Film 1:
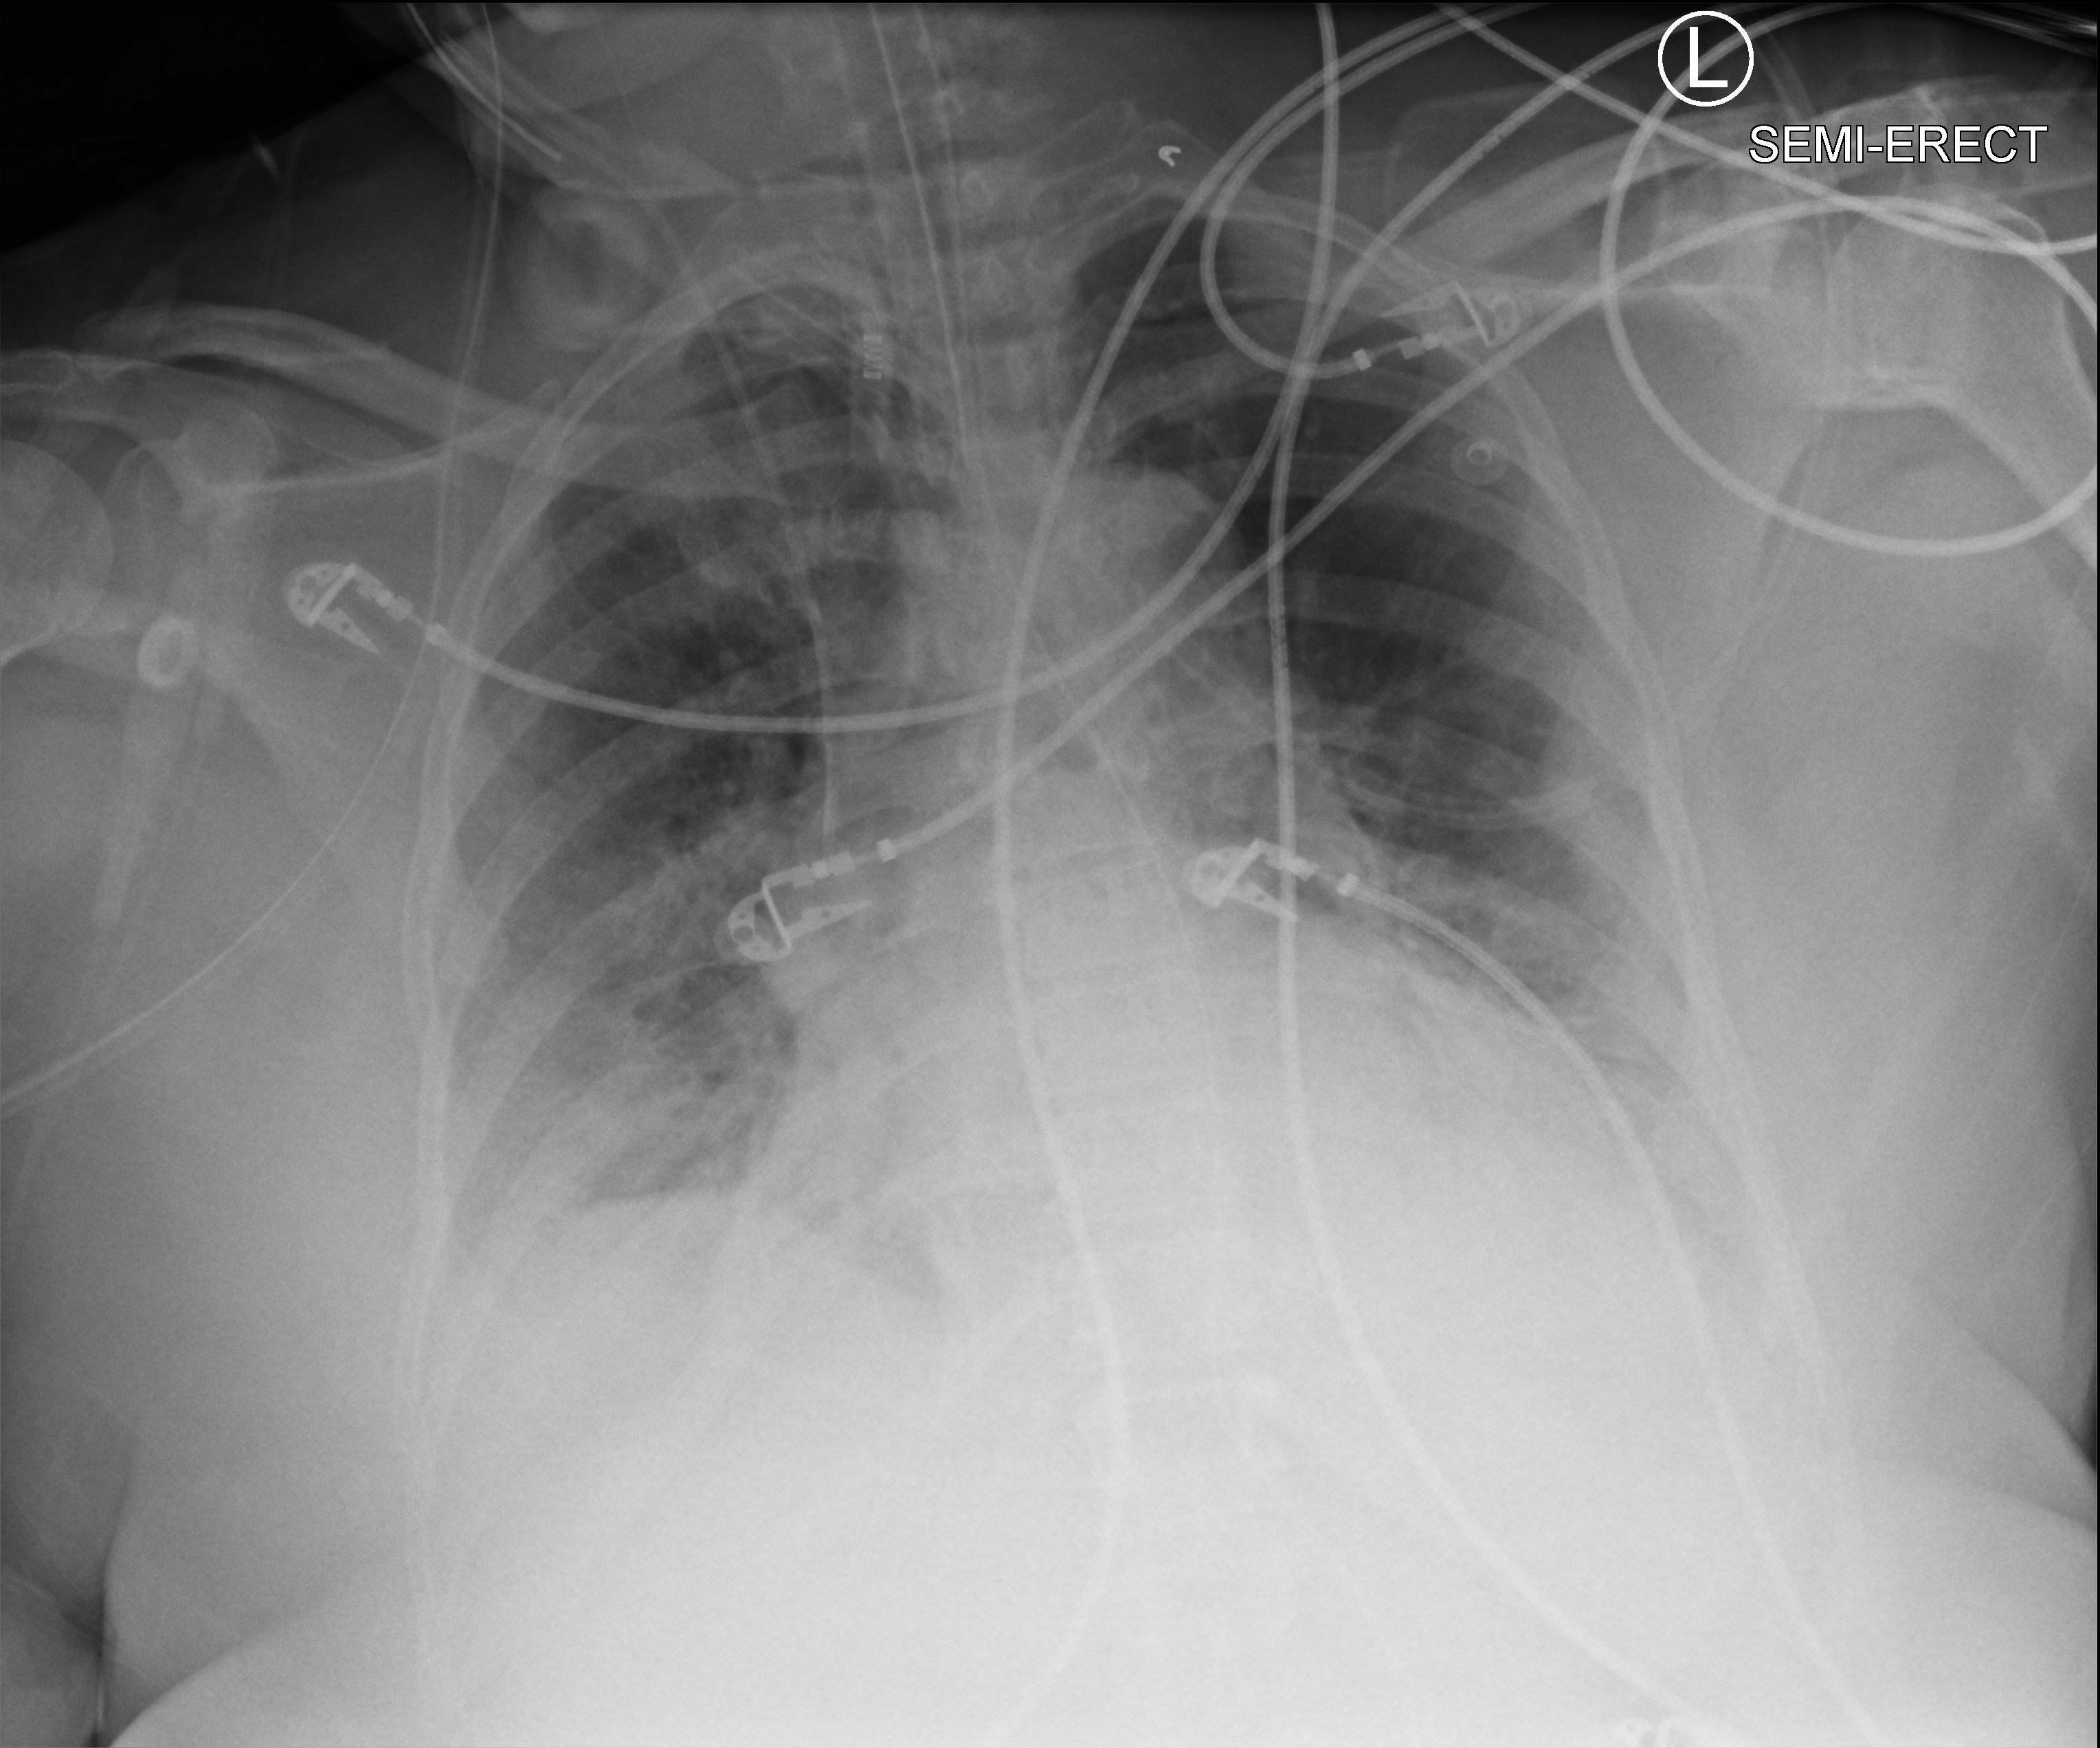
Frontal chest radiograph.
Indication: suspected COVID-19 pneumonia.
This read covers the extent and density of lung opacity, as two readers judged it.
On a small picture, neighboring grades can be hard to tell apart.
Right lung: ground-glass opacity, involving 25–75% (readers differ). Left lung: mixed opacity, mostly ground-glass, involving up to 50% (readers differ).
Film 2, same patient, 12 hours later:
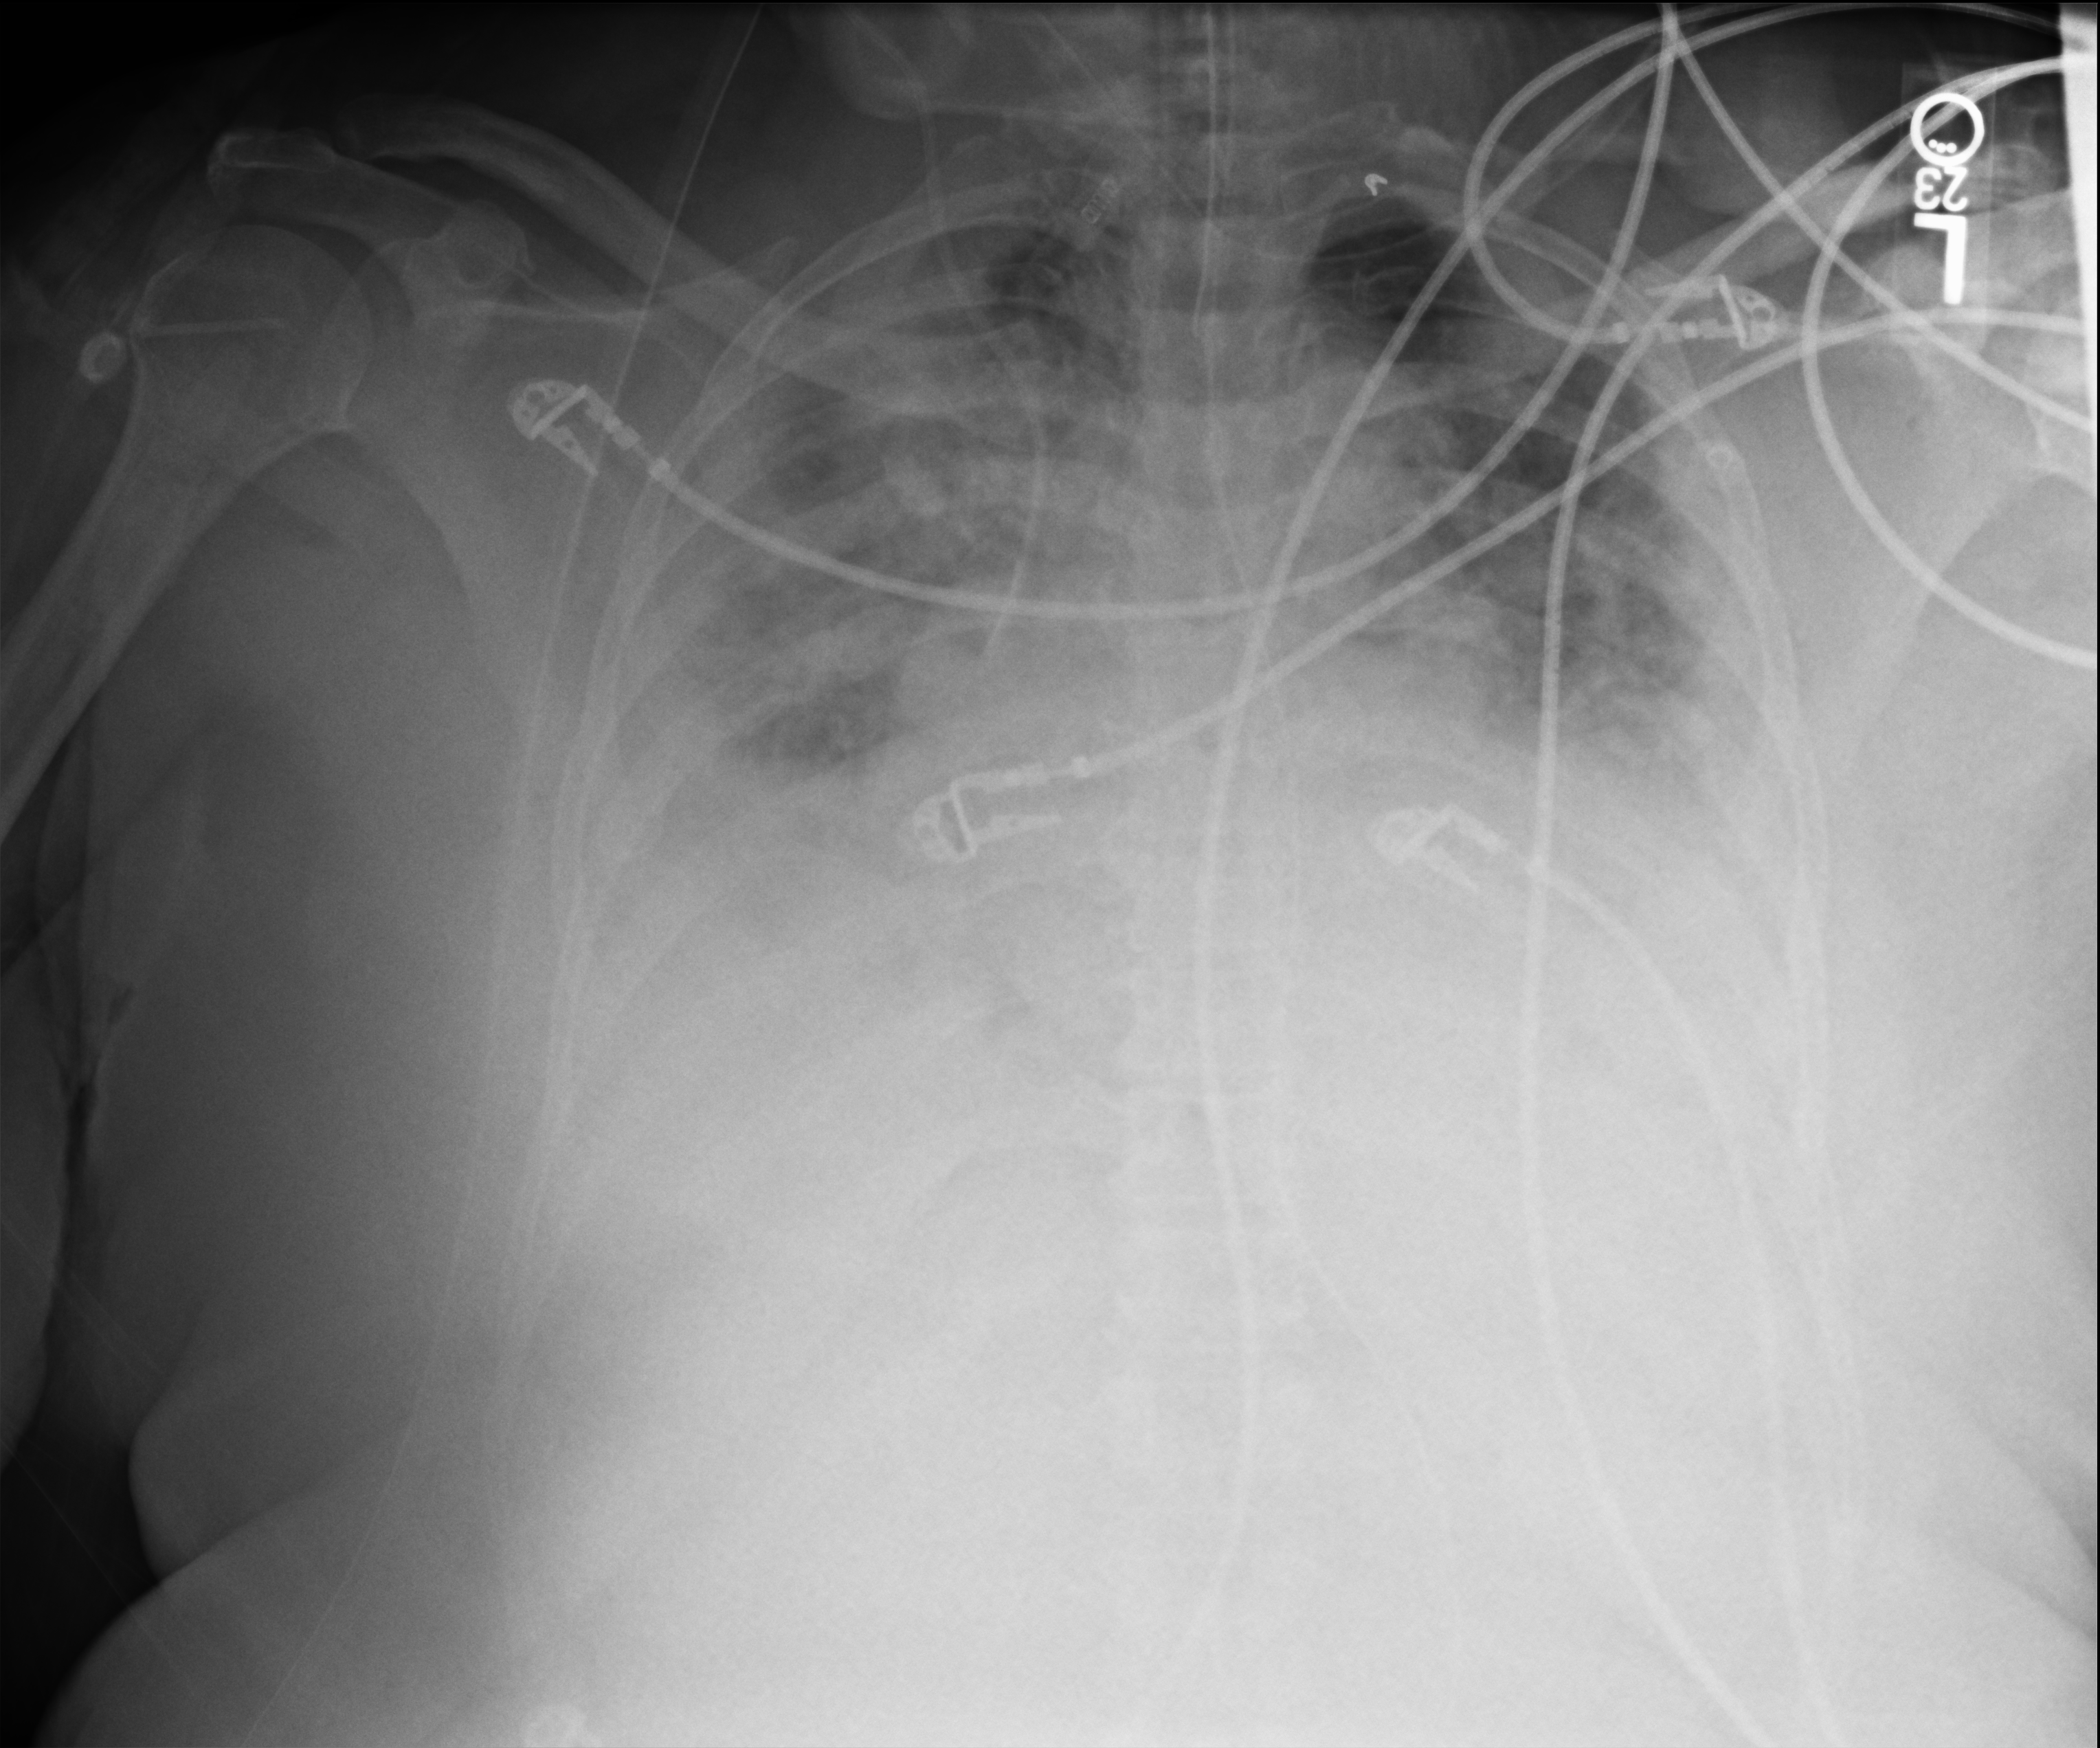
Right lung: mixed opacity, mostly consolidation, involving over 75%. Left lung: mixed opacity, mostly consolidation, involving 51–75%.
Mean total extent rose from 4 of 8 on the first film to 7 on the last.